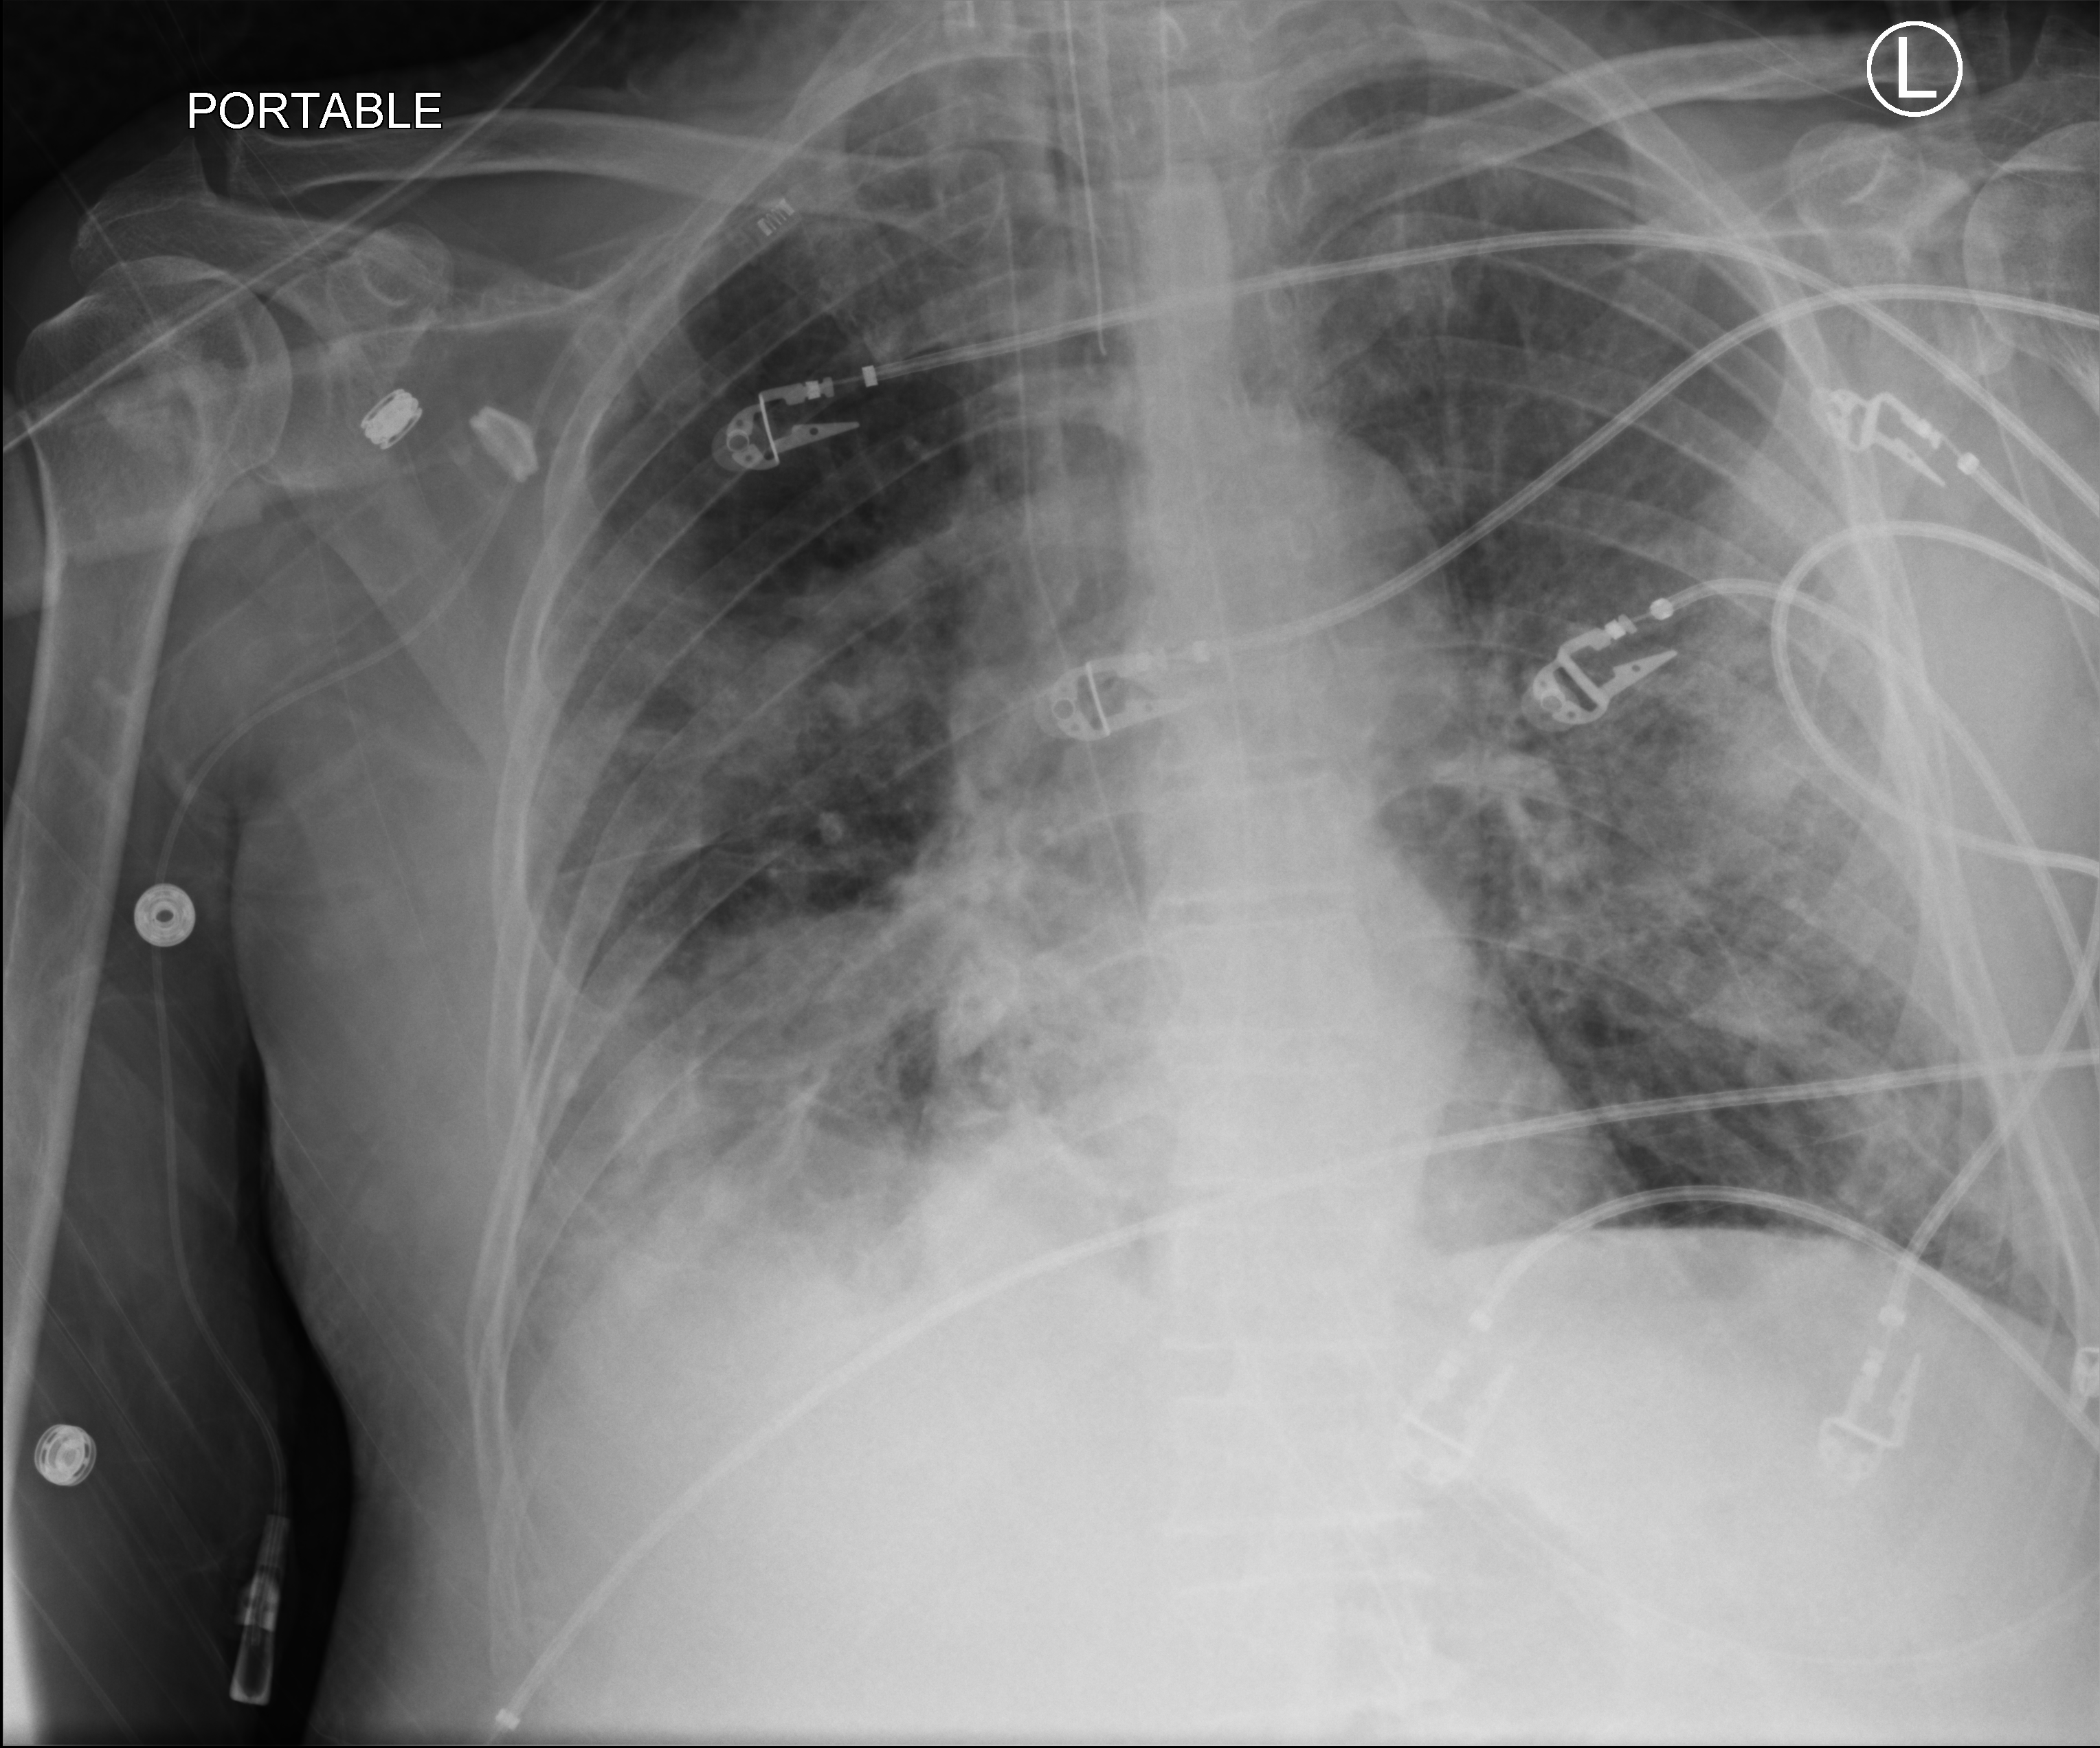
Frontal chest film.
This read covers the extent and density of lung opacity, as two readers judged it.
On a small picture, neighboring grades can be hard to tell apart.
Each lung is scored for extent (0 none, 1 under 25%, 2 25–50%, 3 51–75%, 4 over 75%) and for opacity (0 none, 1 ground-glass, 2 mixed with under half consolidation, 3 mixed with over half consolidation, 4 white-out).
{"reads": [{"right_extent": 3, "right_opacity": 2, "left_extent": 3, "left_opacity": 2}, {"right_extent": 4, "right_opacity": 2, "left_extent": 3, "left_opacity": 2}]}